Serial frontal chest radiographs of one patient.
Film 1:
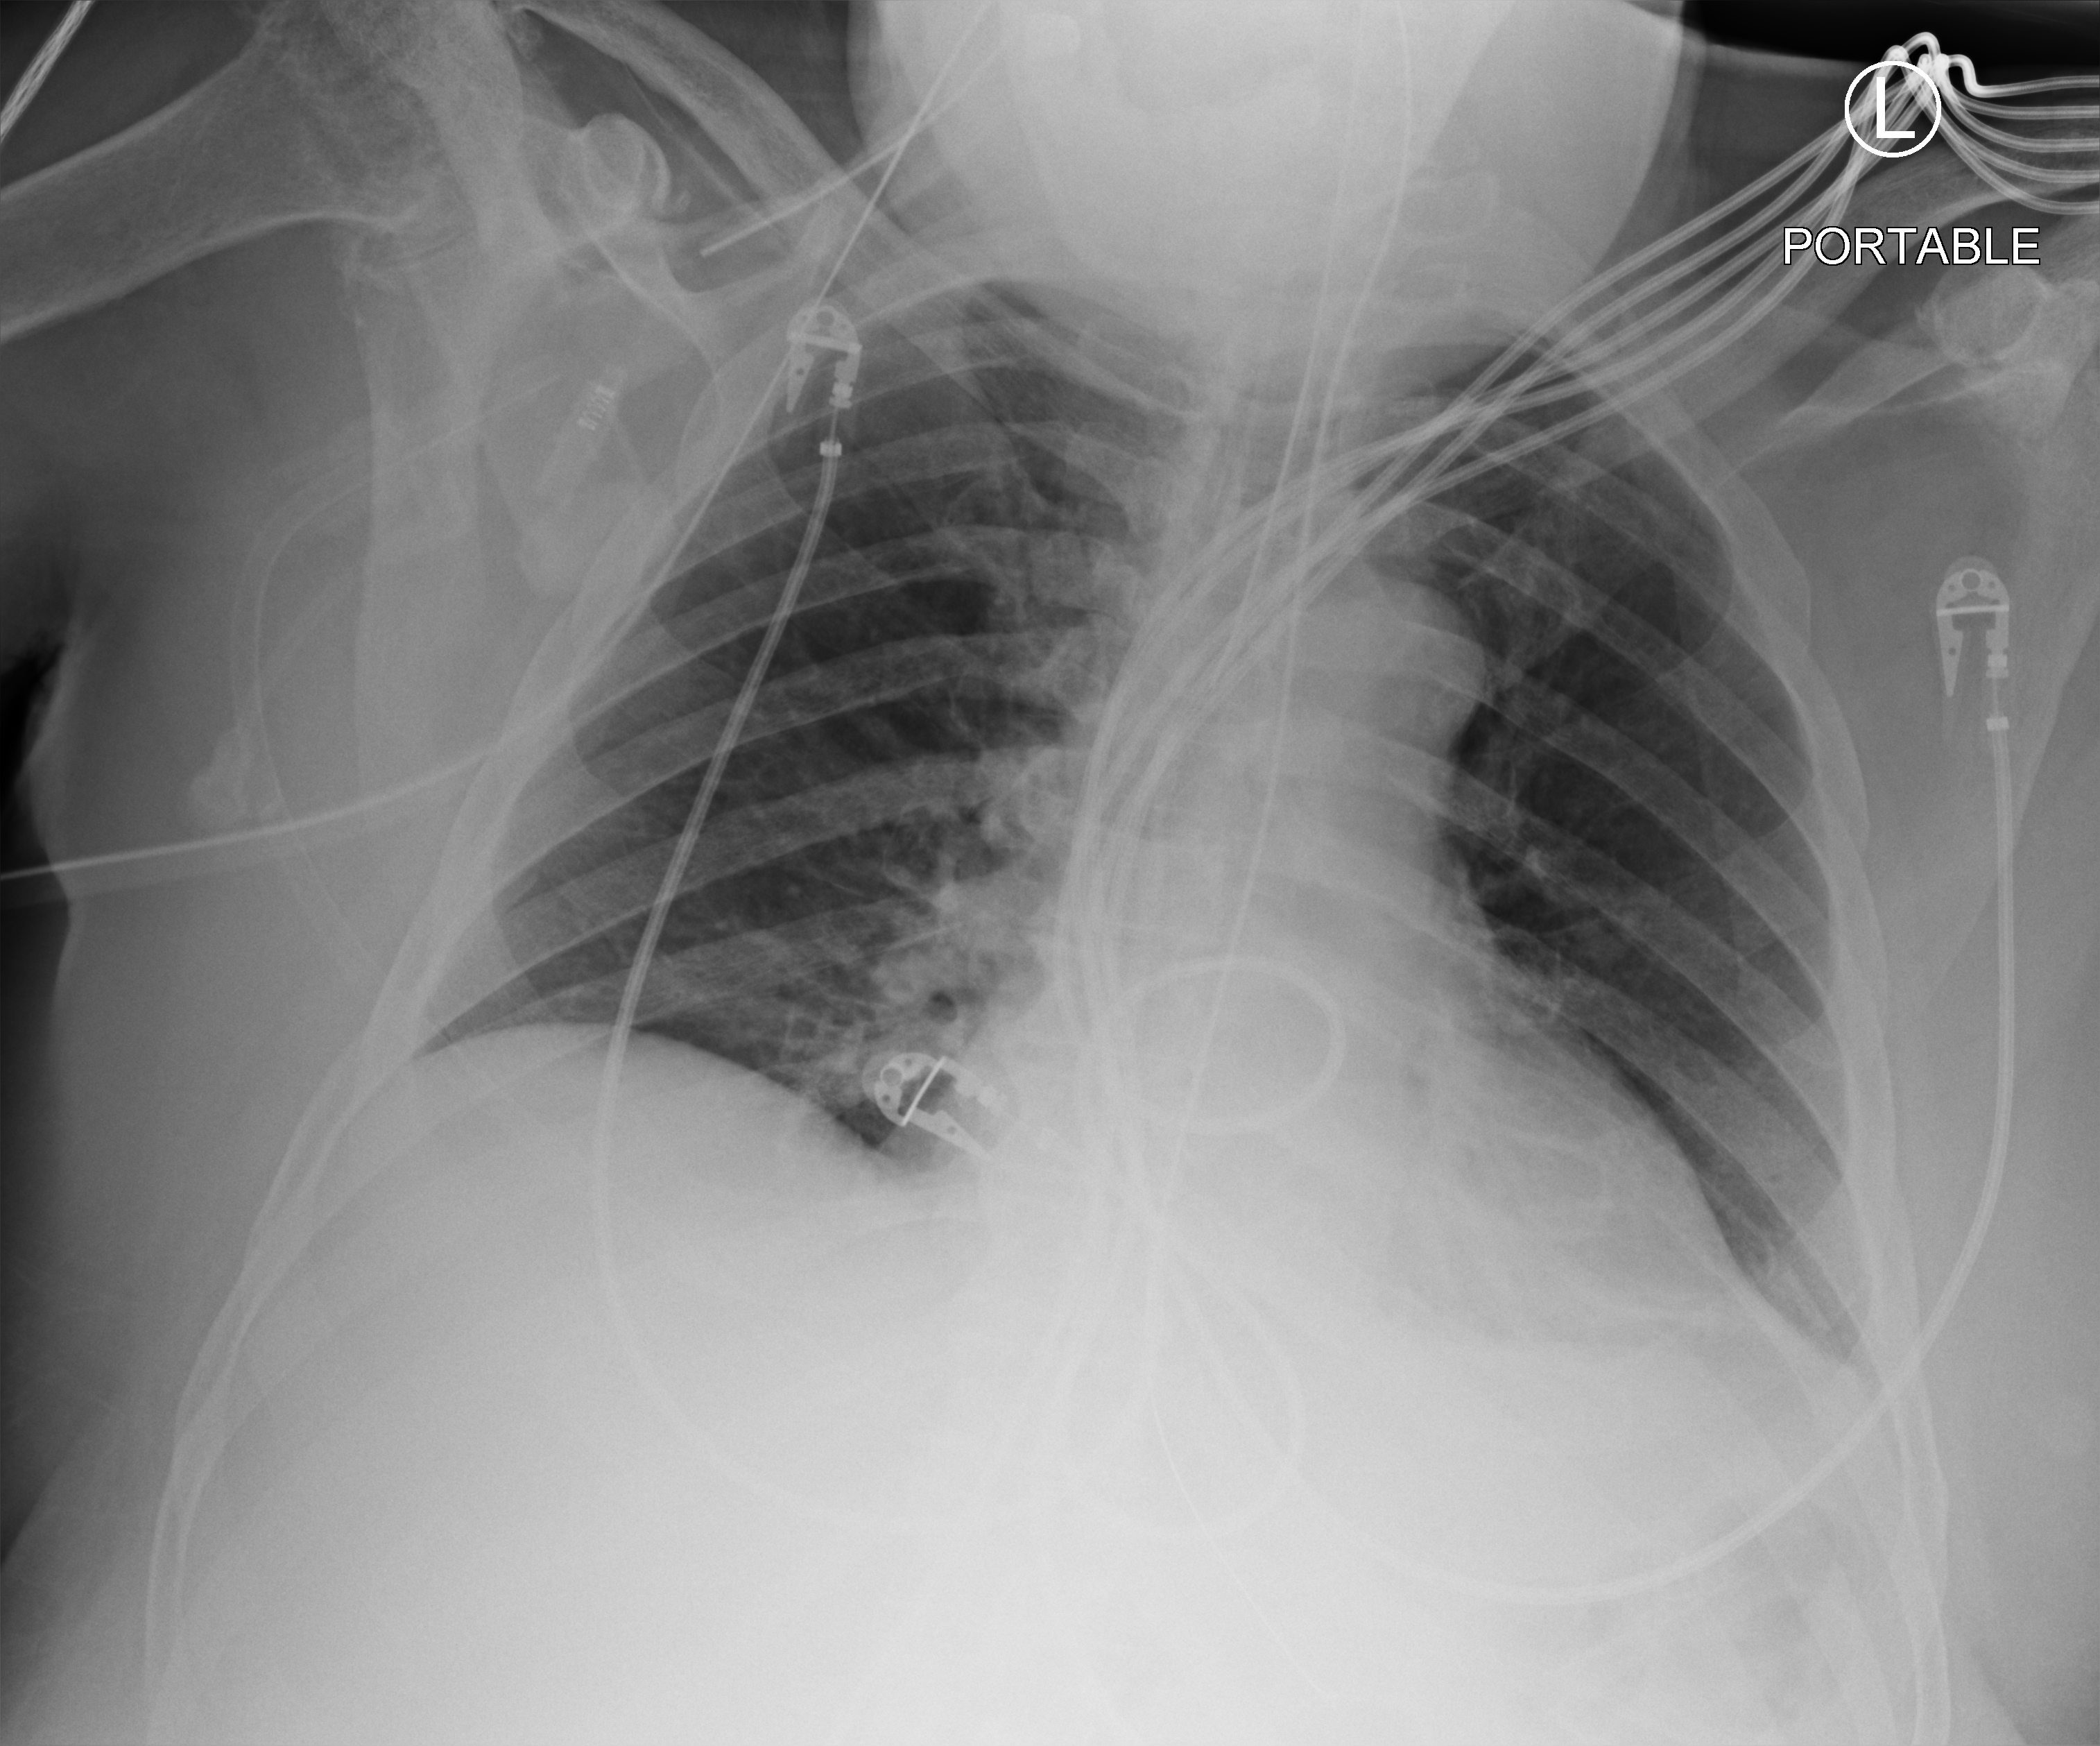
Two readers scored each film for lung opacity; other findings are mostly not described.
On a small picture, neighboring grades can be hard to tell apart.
Right lung: clear. Left lung: ground-glass opacity, involving under 25%.
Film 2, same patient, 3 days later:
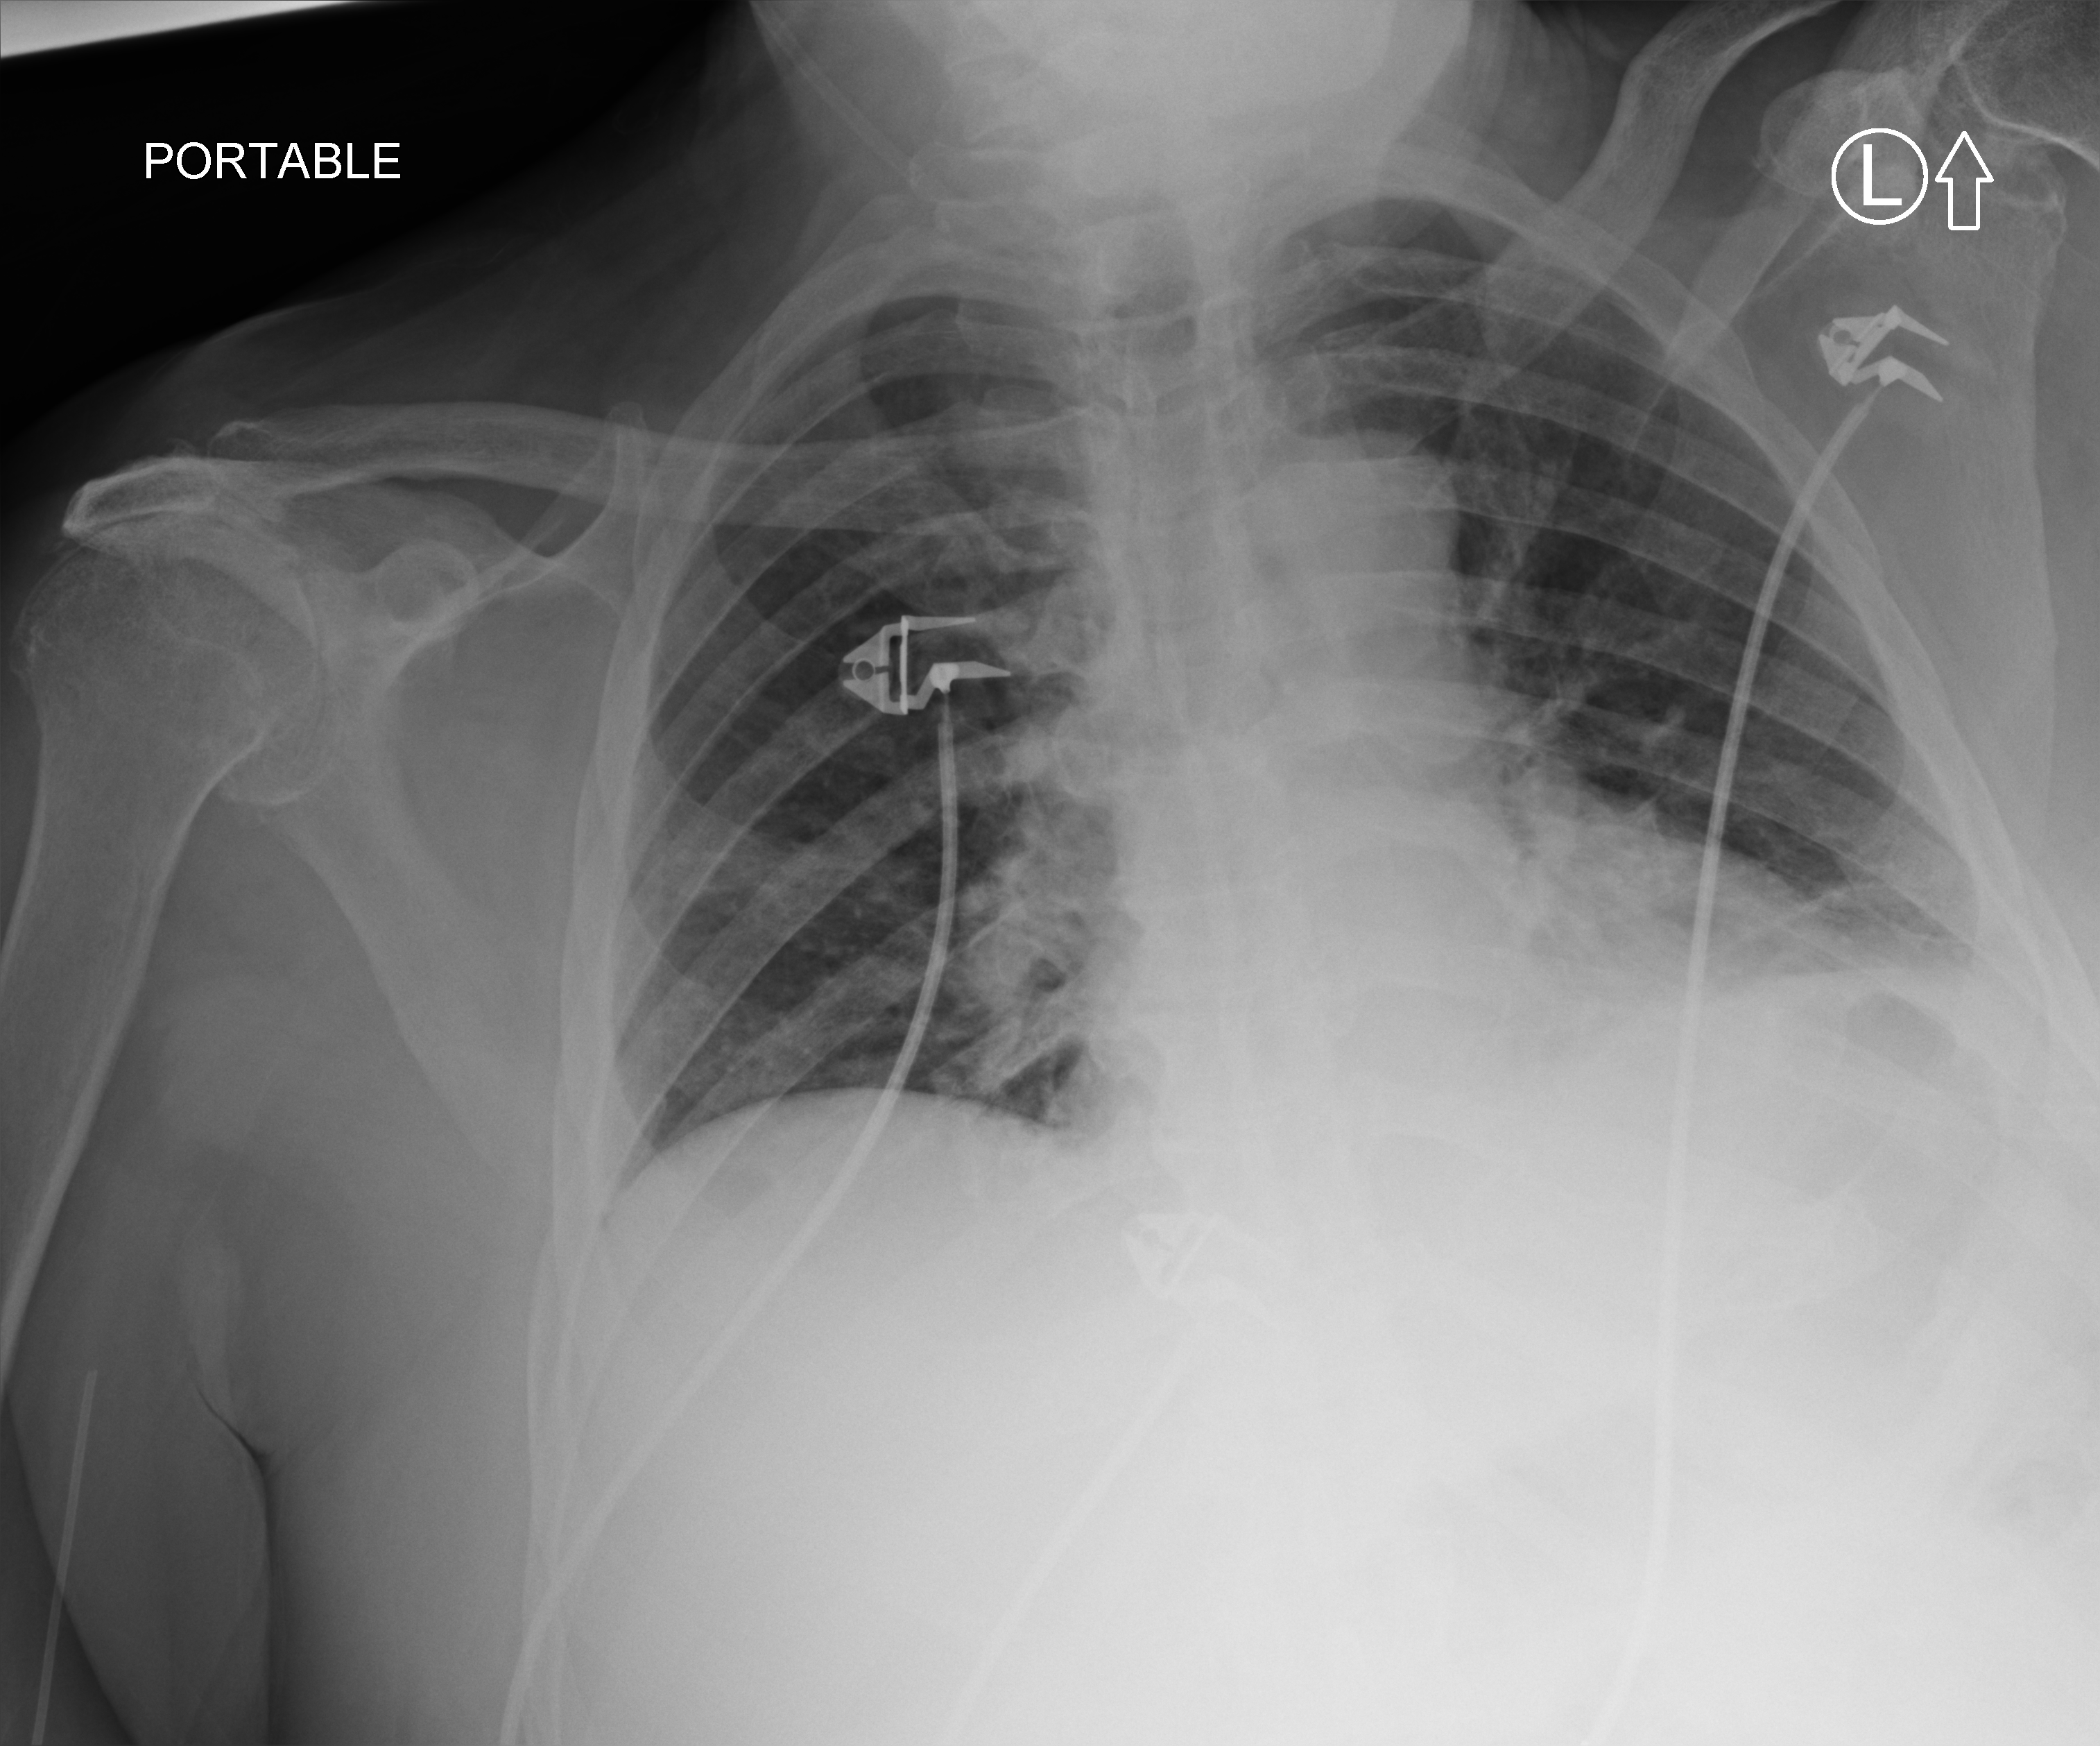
Right lung: clear. Left lung: ground-glass opacity, involving under 25%.
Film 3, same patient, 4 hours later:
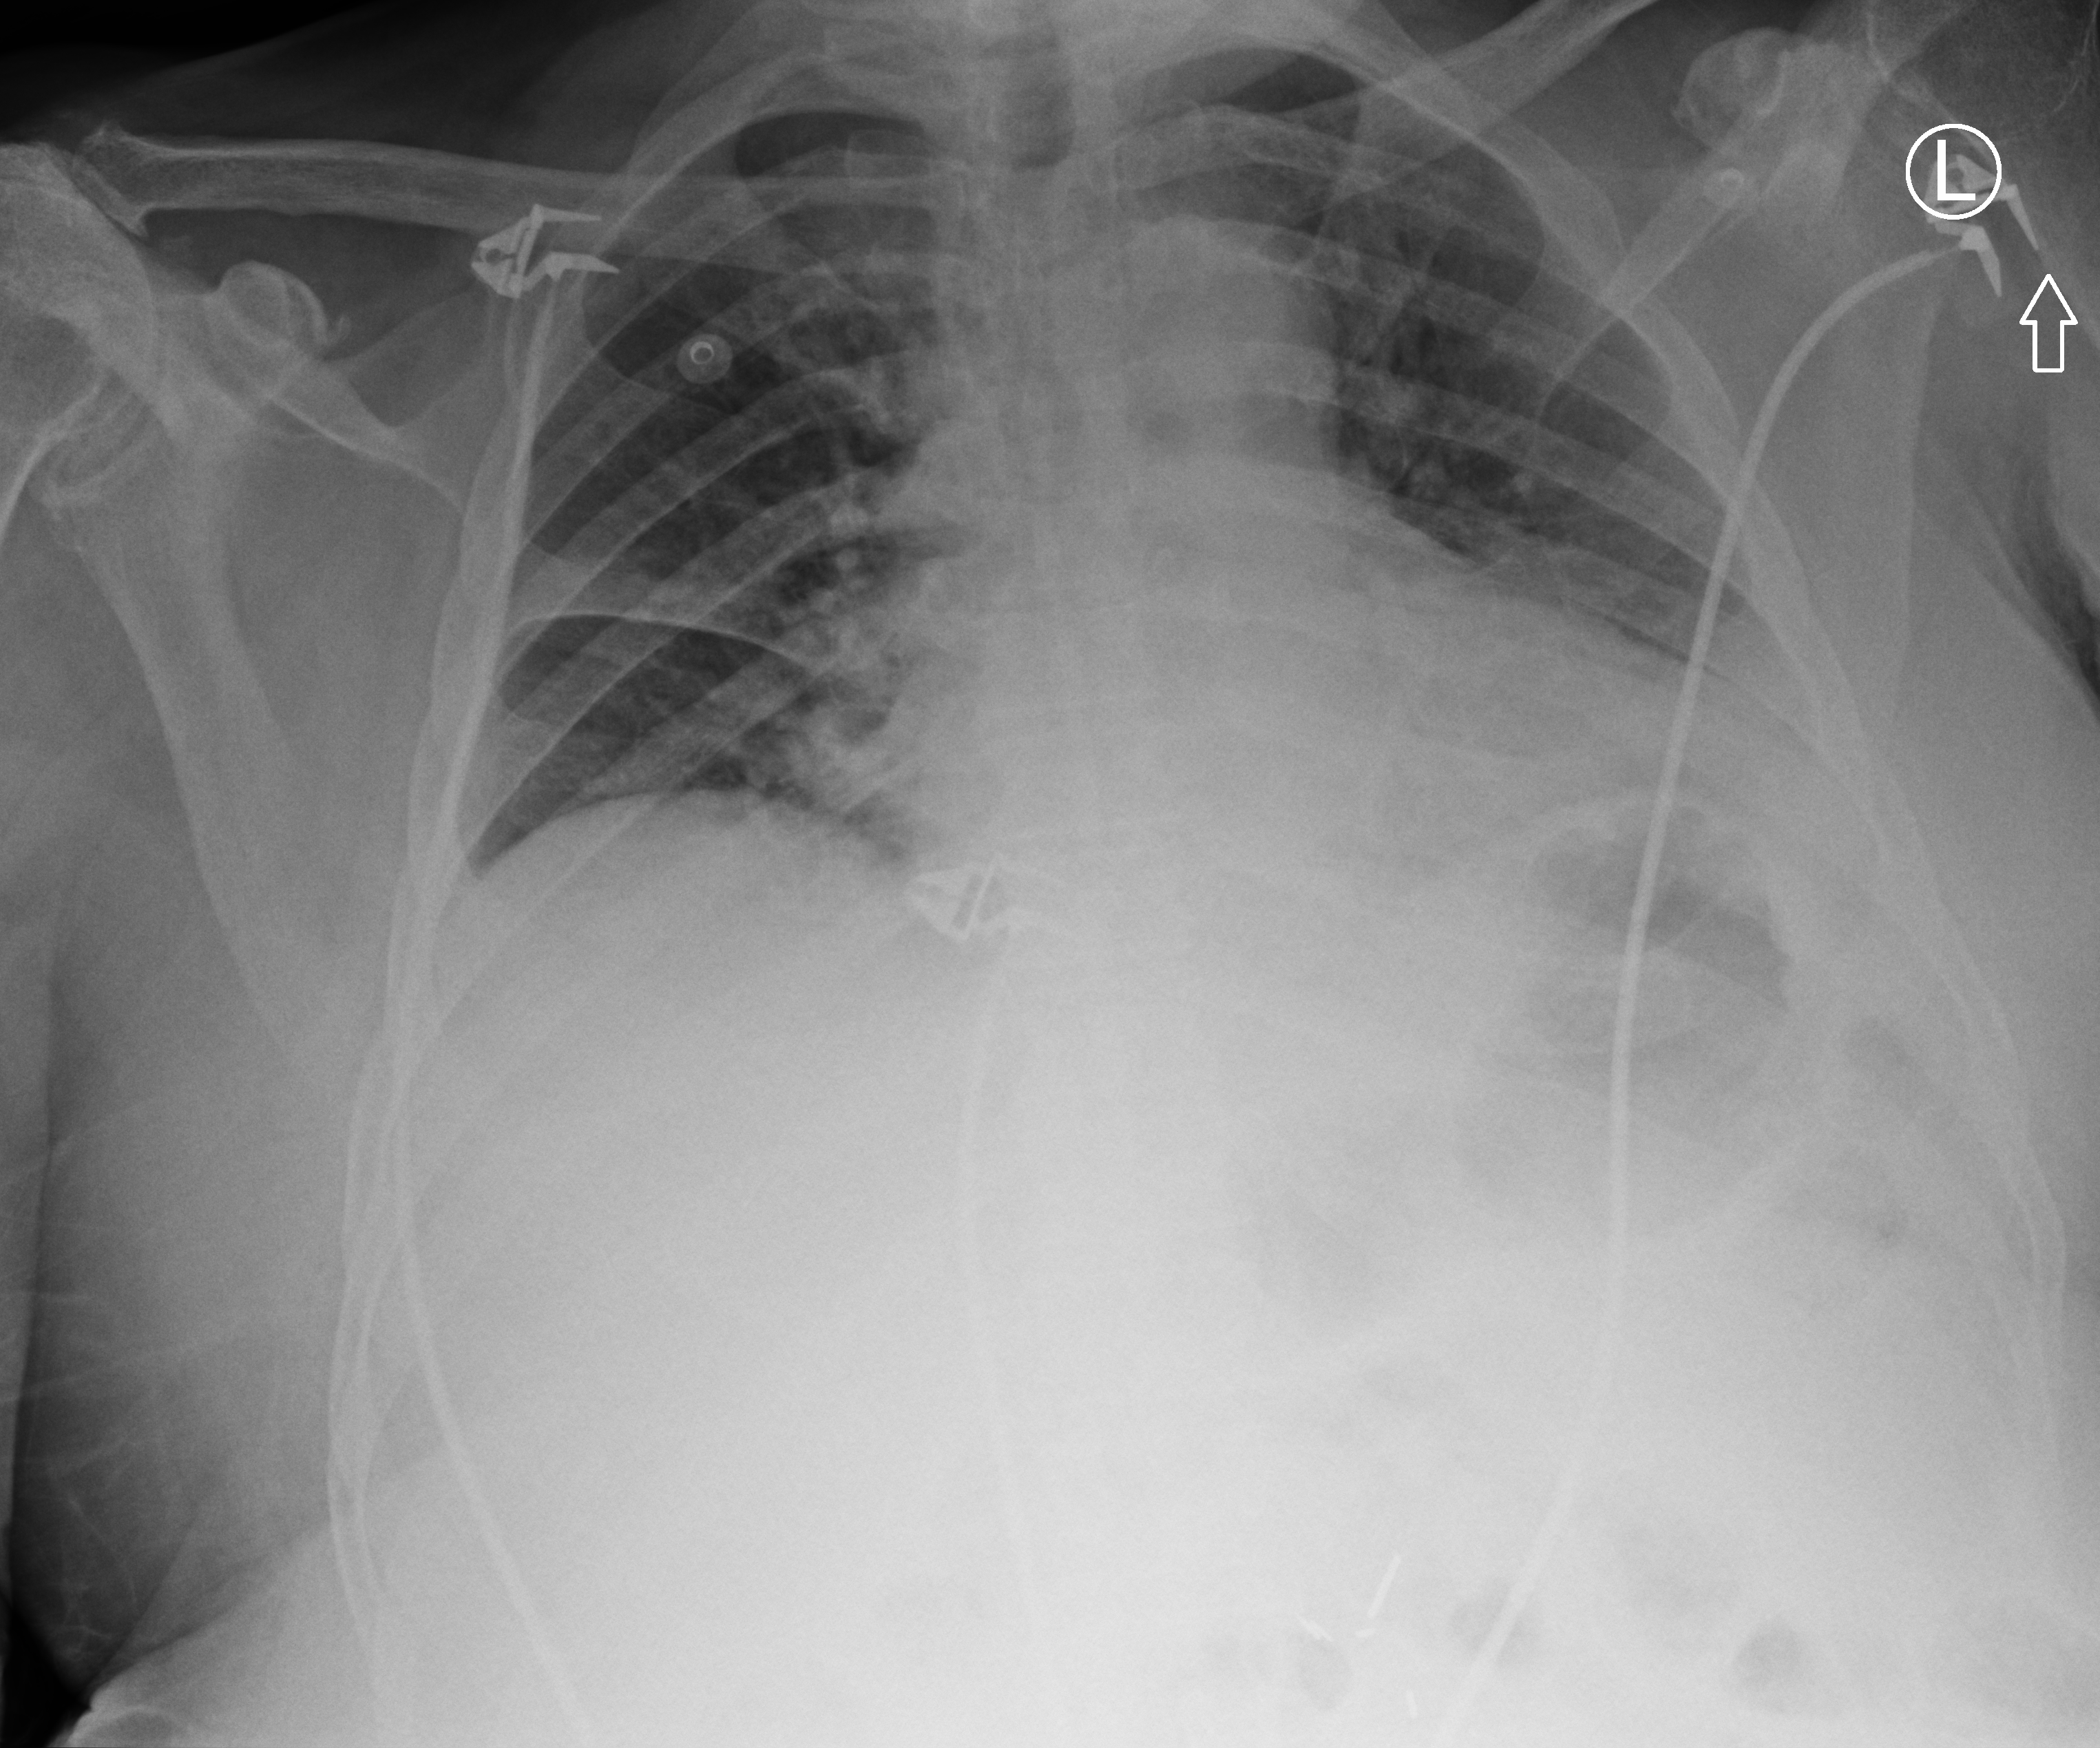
Right lung: ground-glass opacity, involving under 25%. Left lung: ground-glass opacity, involving under 25%.
Mean total extent rose from 1 of 8 on the first film to 2 on the last.